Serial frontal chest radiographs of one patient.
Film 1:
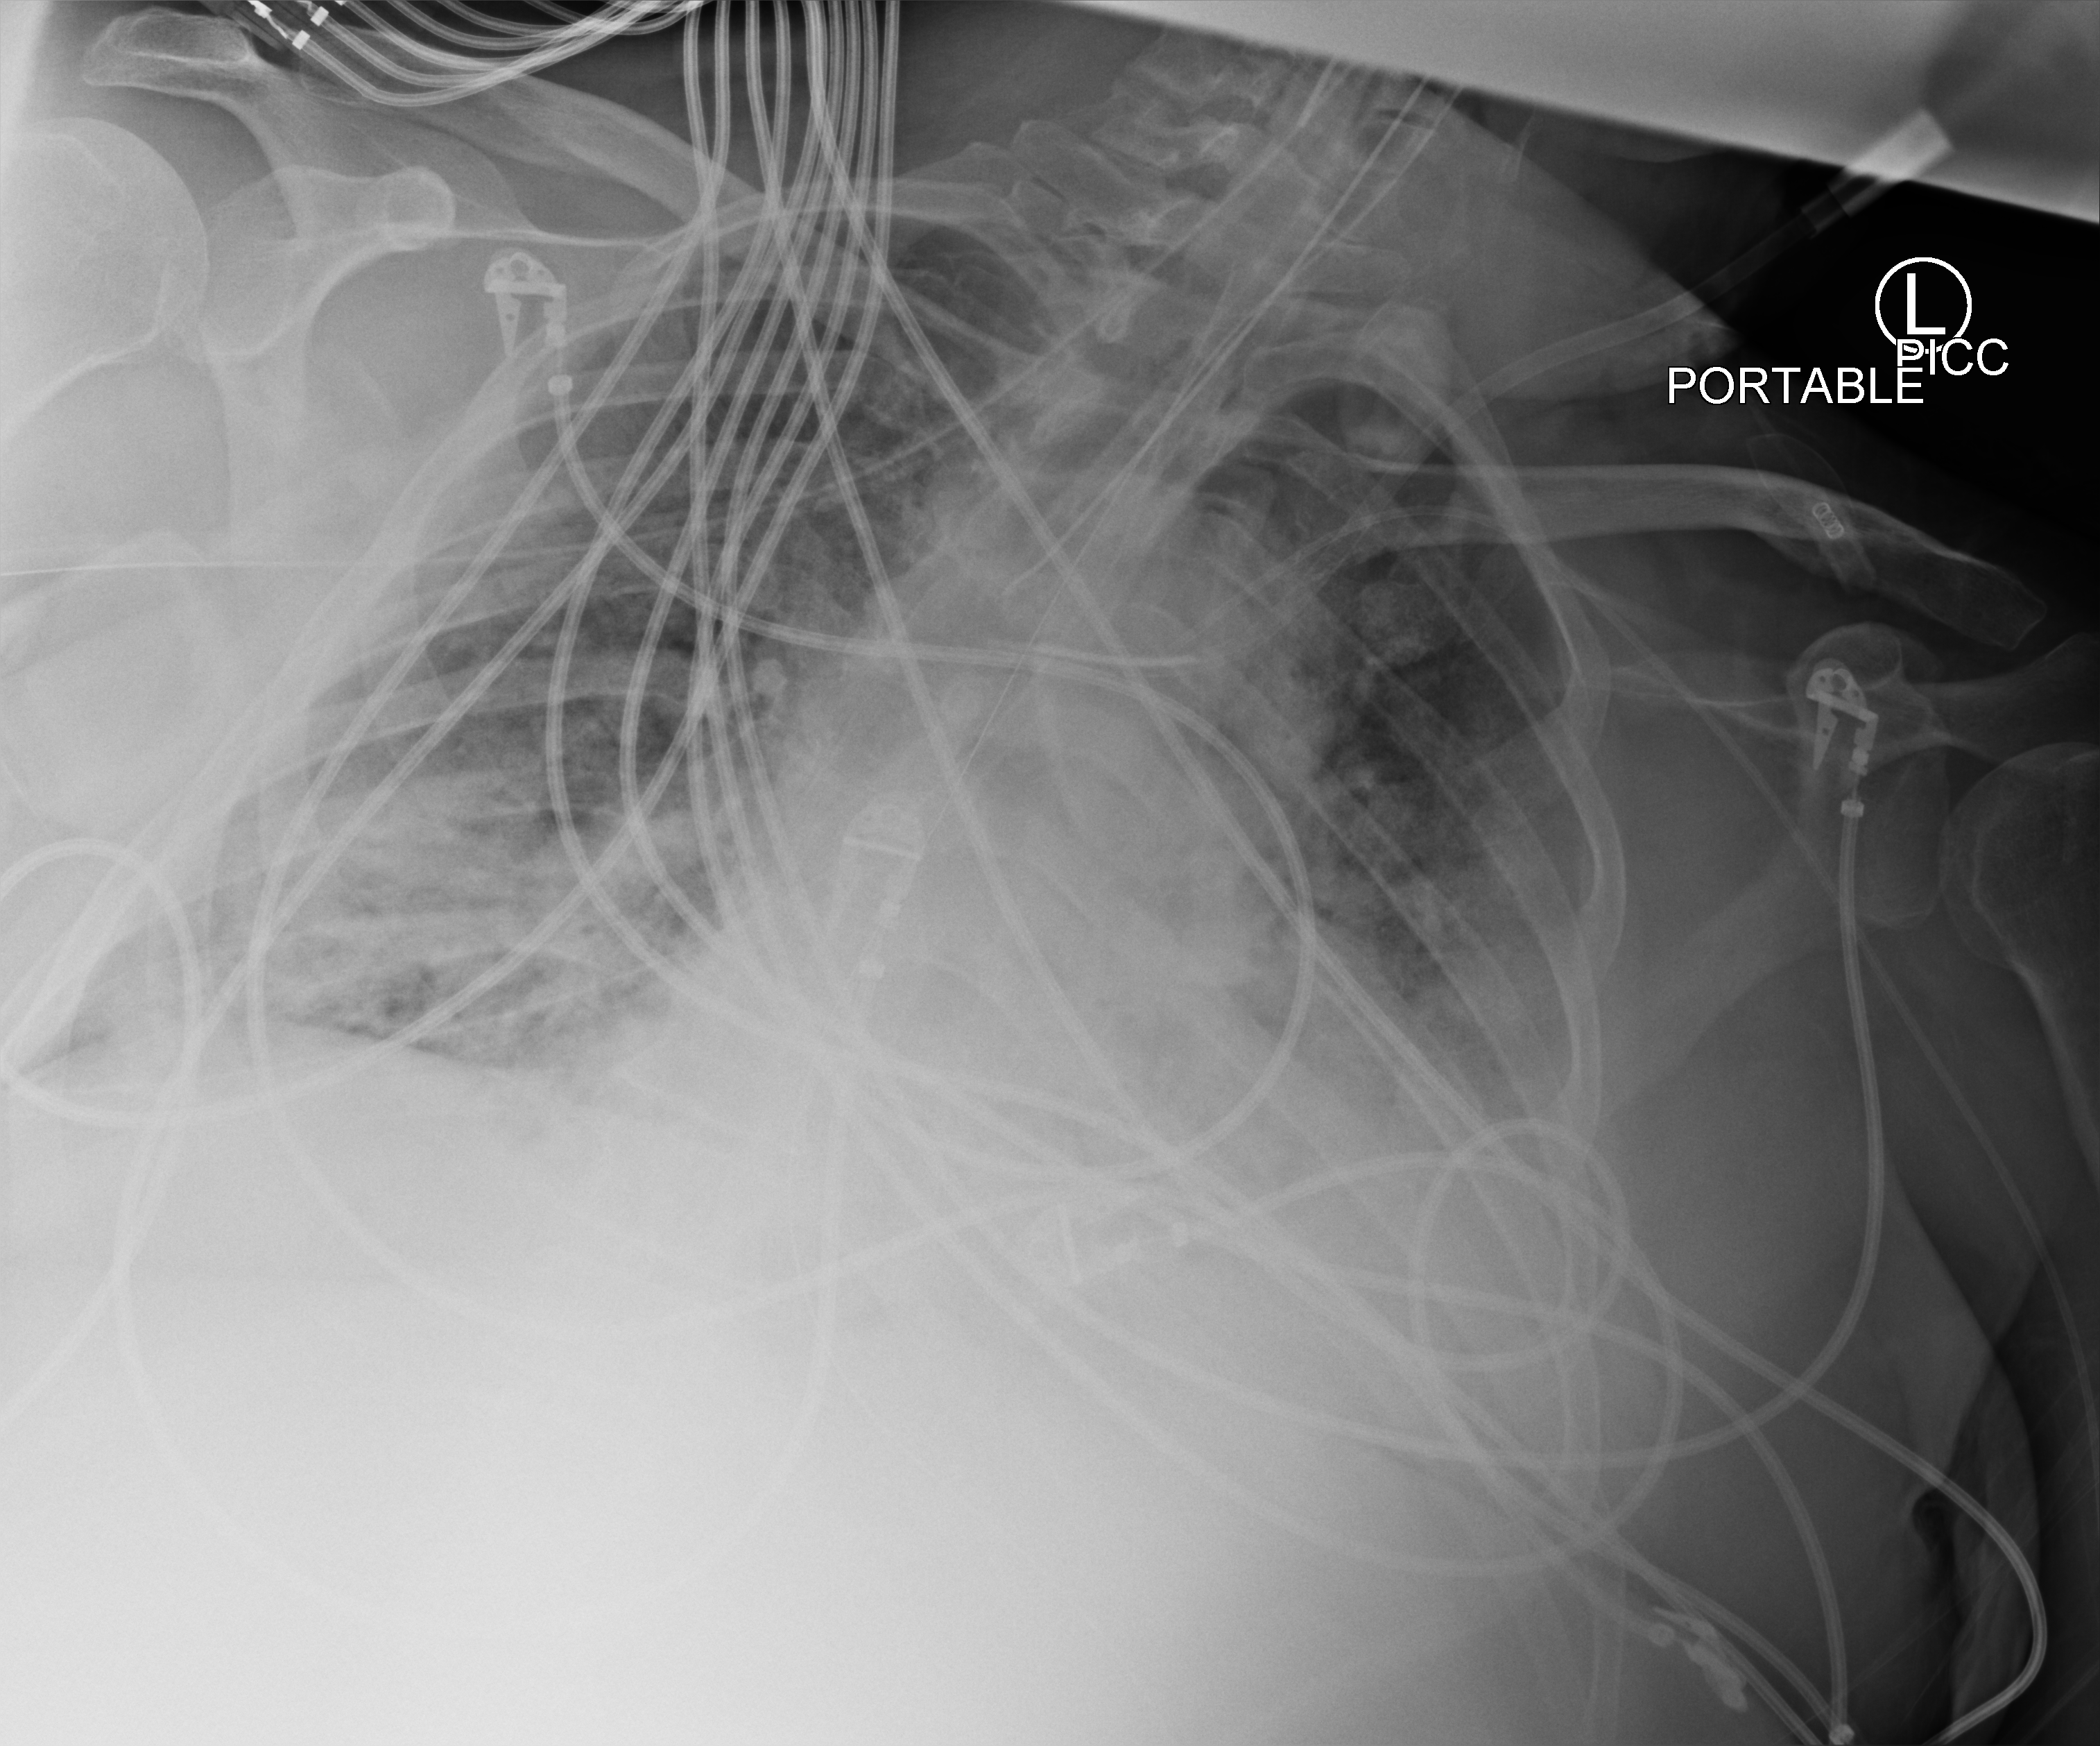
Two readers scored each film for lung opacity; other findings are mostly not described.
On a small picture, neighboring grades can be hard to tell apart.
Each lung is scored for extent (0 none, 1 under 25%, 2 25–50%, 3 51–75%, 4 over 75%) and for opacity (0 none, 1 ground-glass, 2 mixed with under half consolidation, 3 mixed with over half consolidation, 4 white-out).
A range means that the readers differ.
Right lung extent 2–3, opacity 2; left lung extent 2–3, opacity 2. Mean totals: extent 5 of 8, opacity 4 of 8.
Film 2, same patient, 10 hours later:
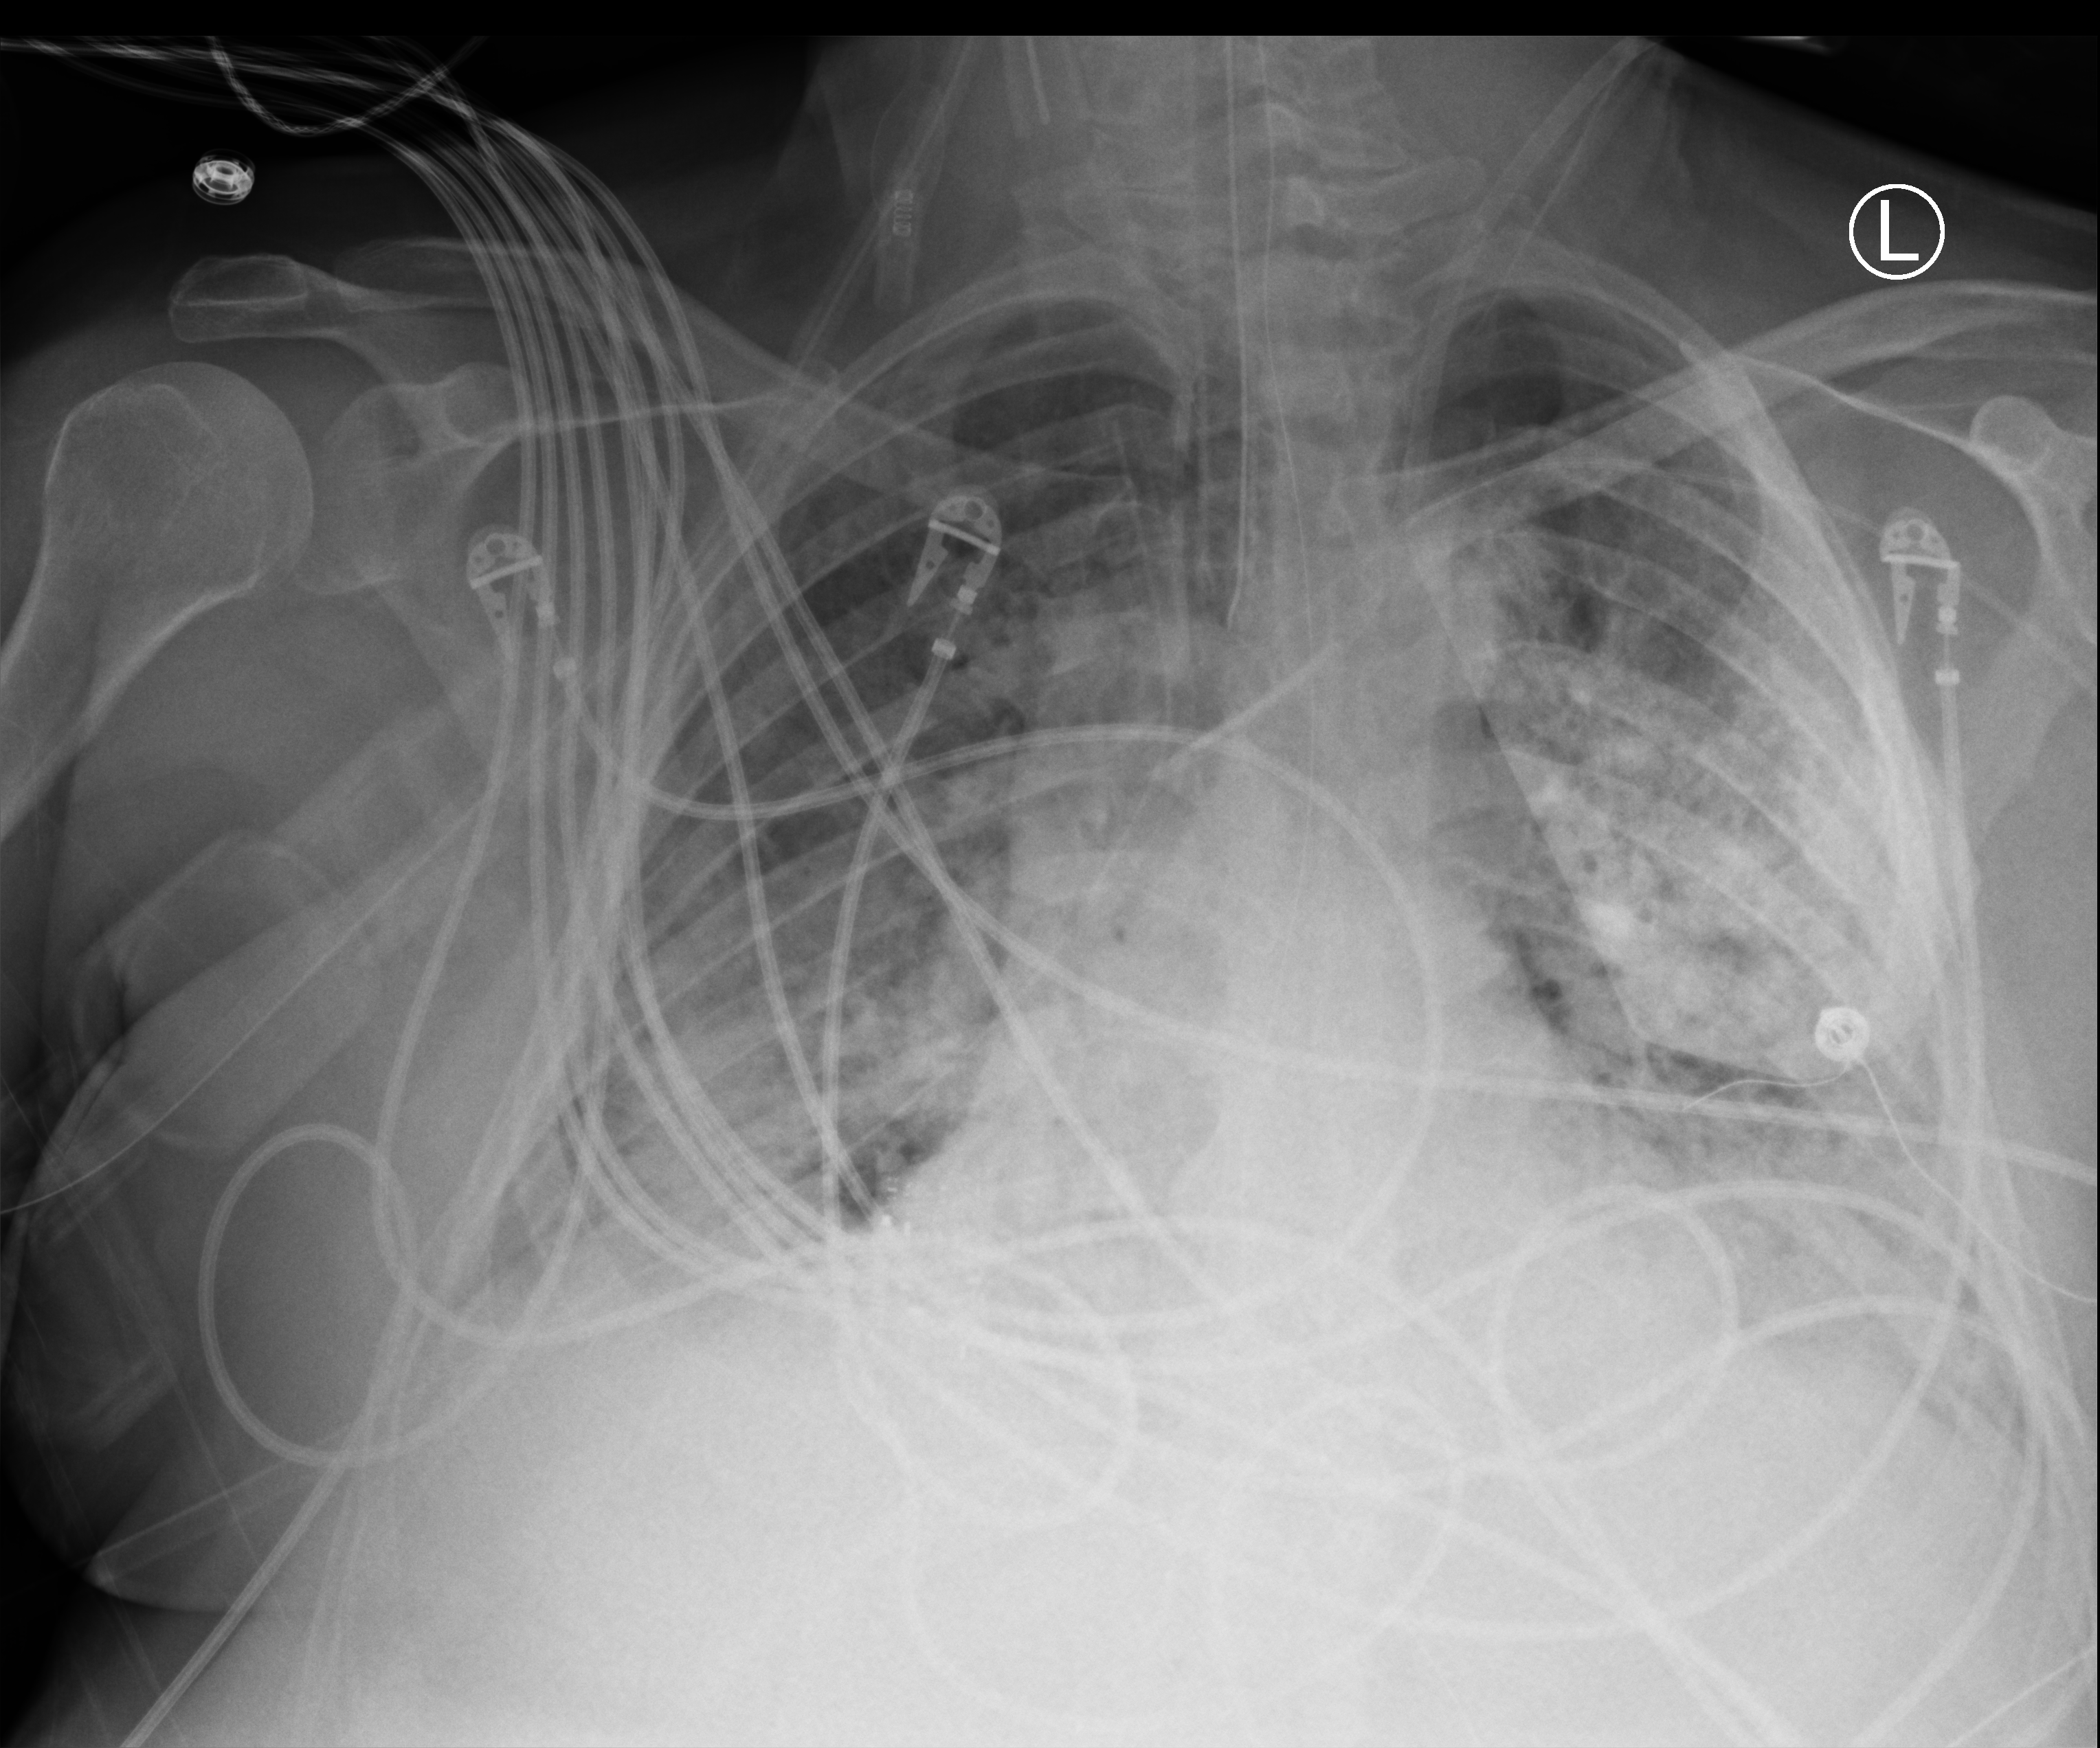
Right lung extent 3, opacity 2; left lung extent 3, opacity 3. Mean totals: extent 6 of 8, opacity 5 of 8.
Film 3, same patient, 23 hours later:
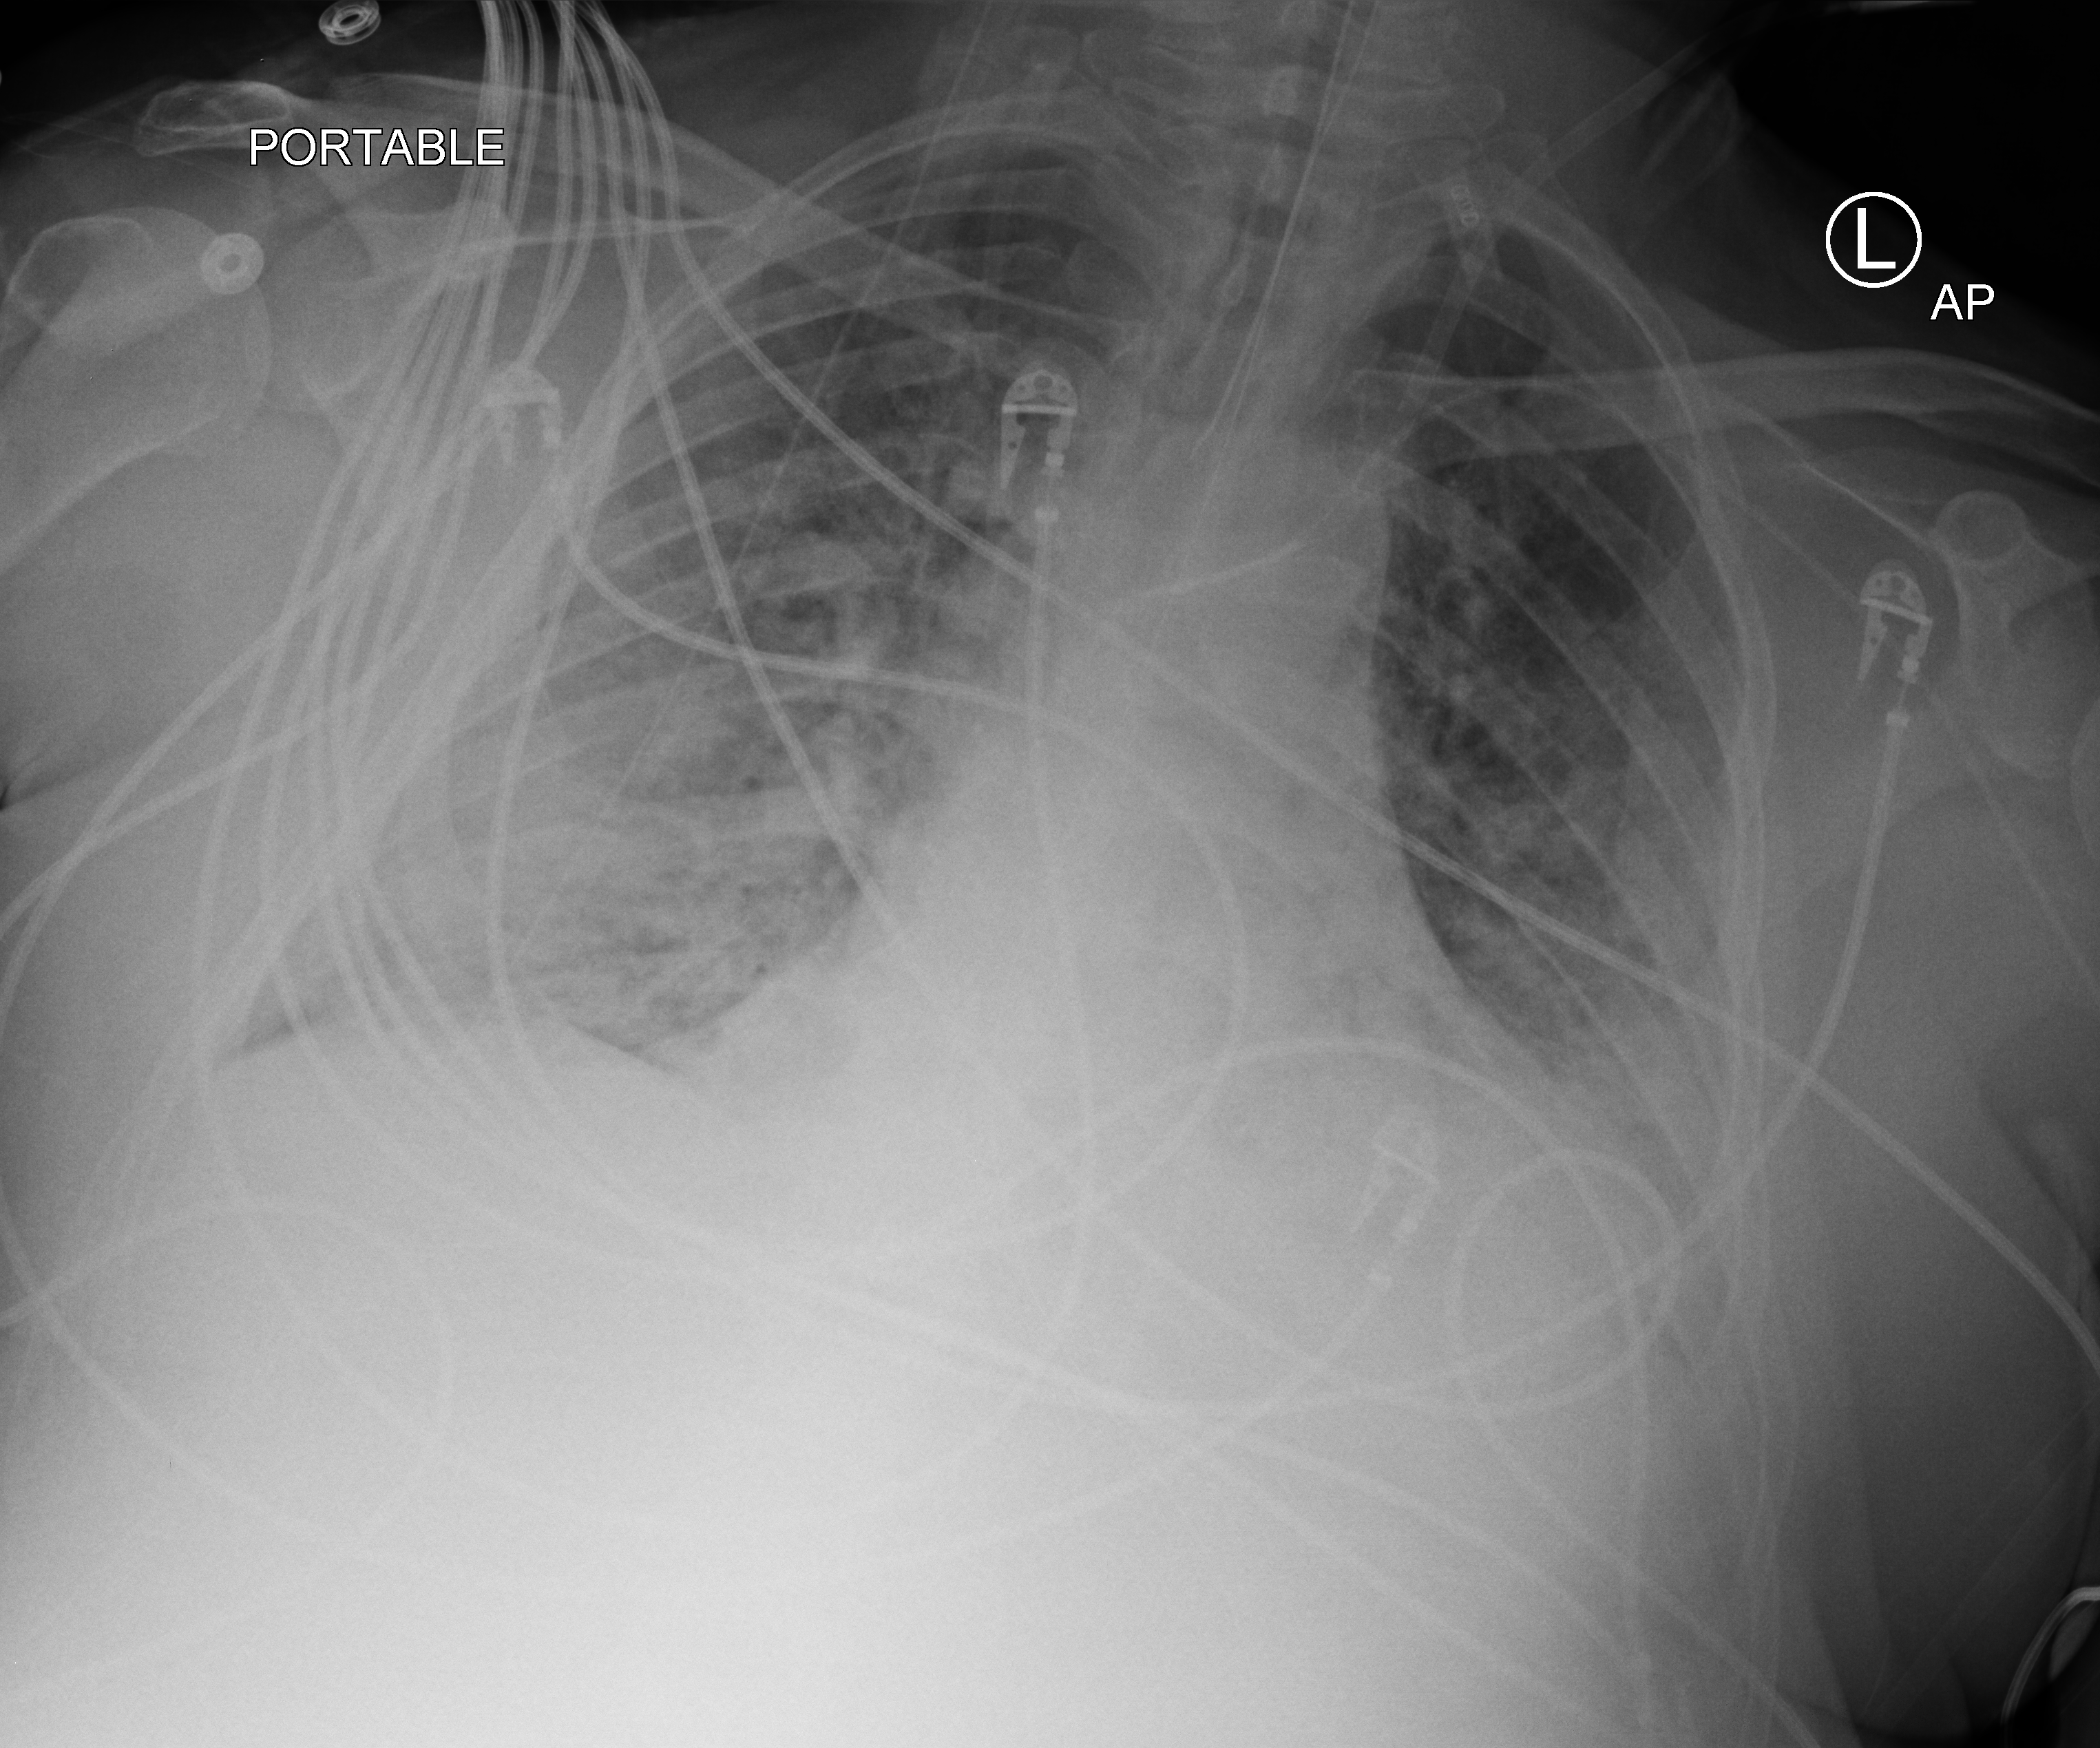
Right lung extent 3, opacity 2; left lung extent 3, opacity 2. Mean totals: extent 6 of 8, opacity 4 of 8.
Mean total extent rose from 5 of 8 on the first film to 6 on the last.